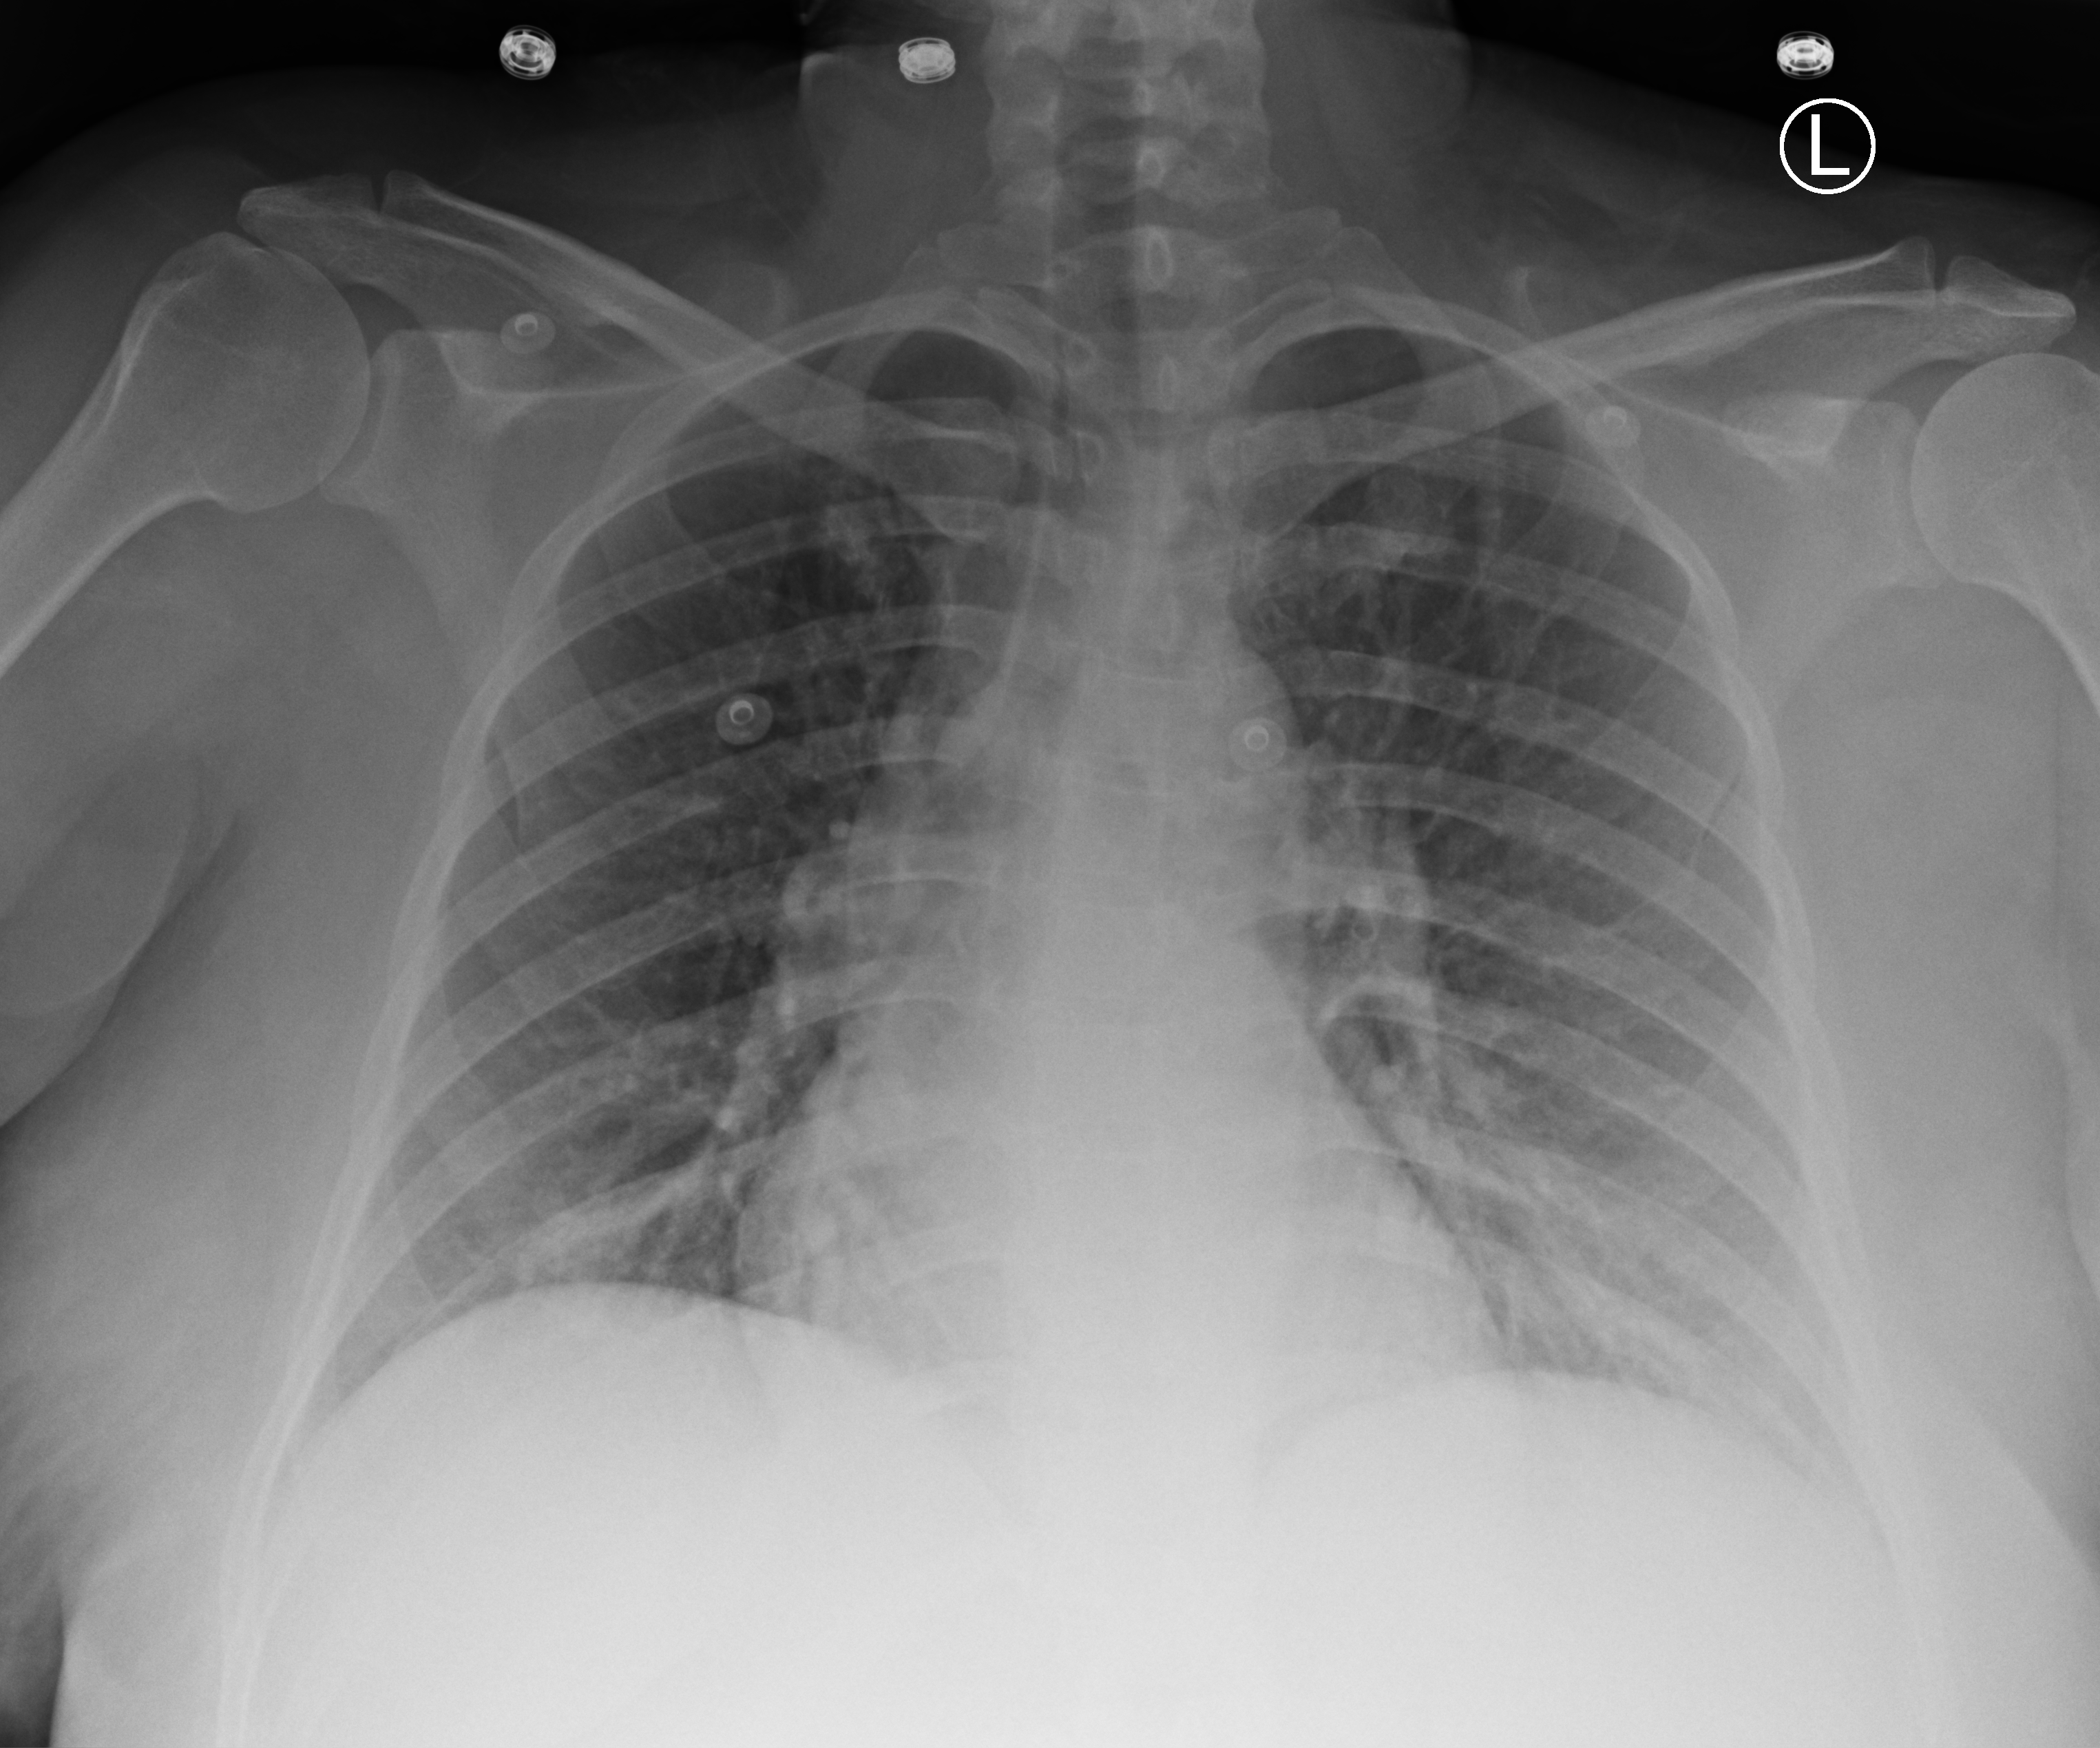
Frontal chest radiograph.
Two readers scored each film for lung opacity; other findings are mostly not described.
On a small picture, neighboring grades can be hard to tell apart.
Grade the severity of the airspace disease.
Right lung: one reader saw mixed opacity, mostly ground-glass, involving under 25%; the other saw ground-glass opacity, involving under 25%. Left lung: one reader saw mixed opacity, mostly ground-glass, involving 25–50%; the other saw ground-glass opacity, involving 25–50%.